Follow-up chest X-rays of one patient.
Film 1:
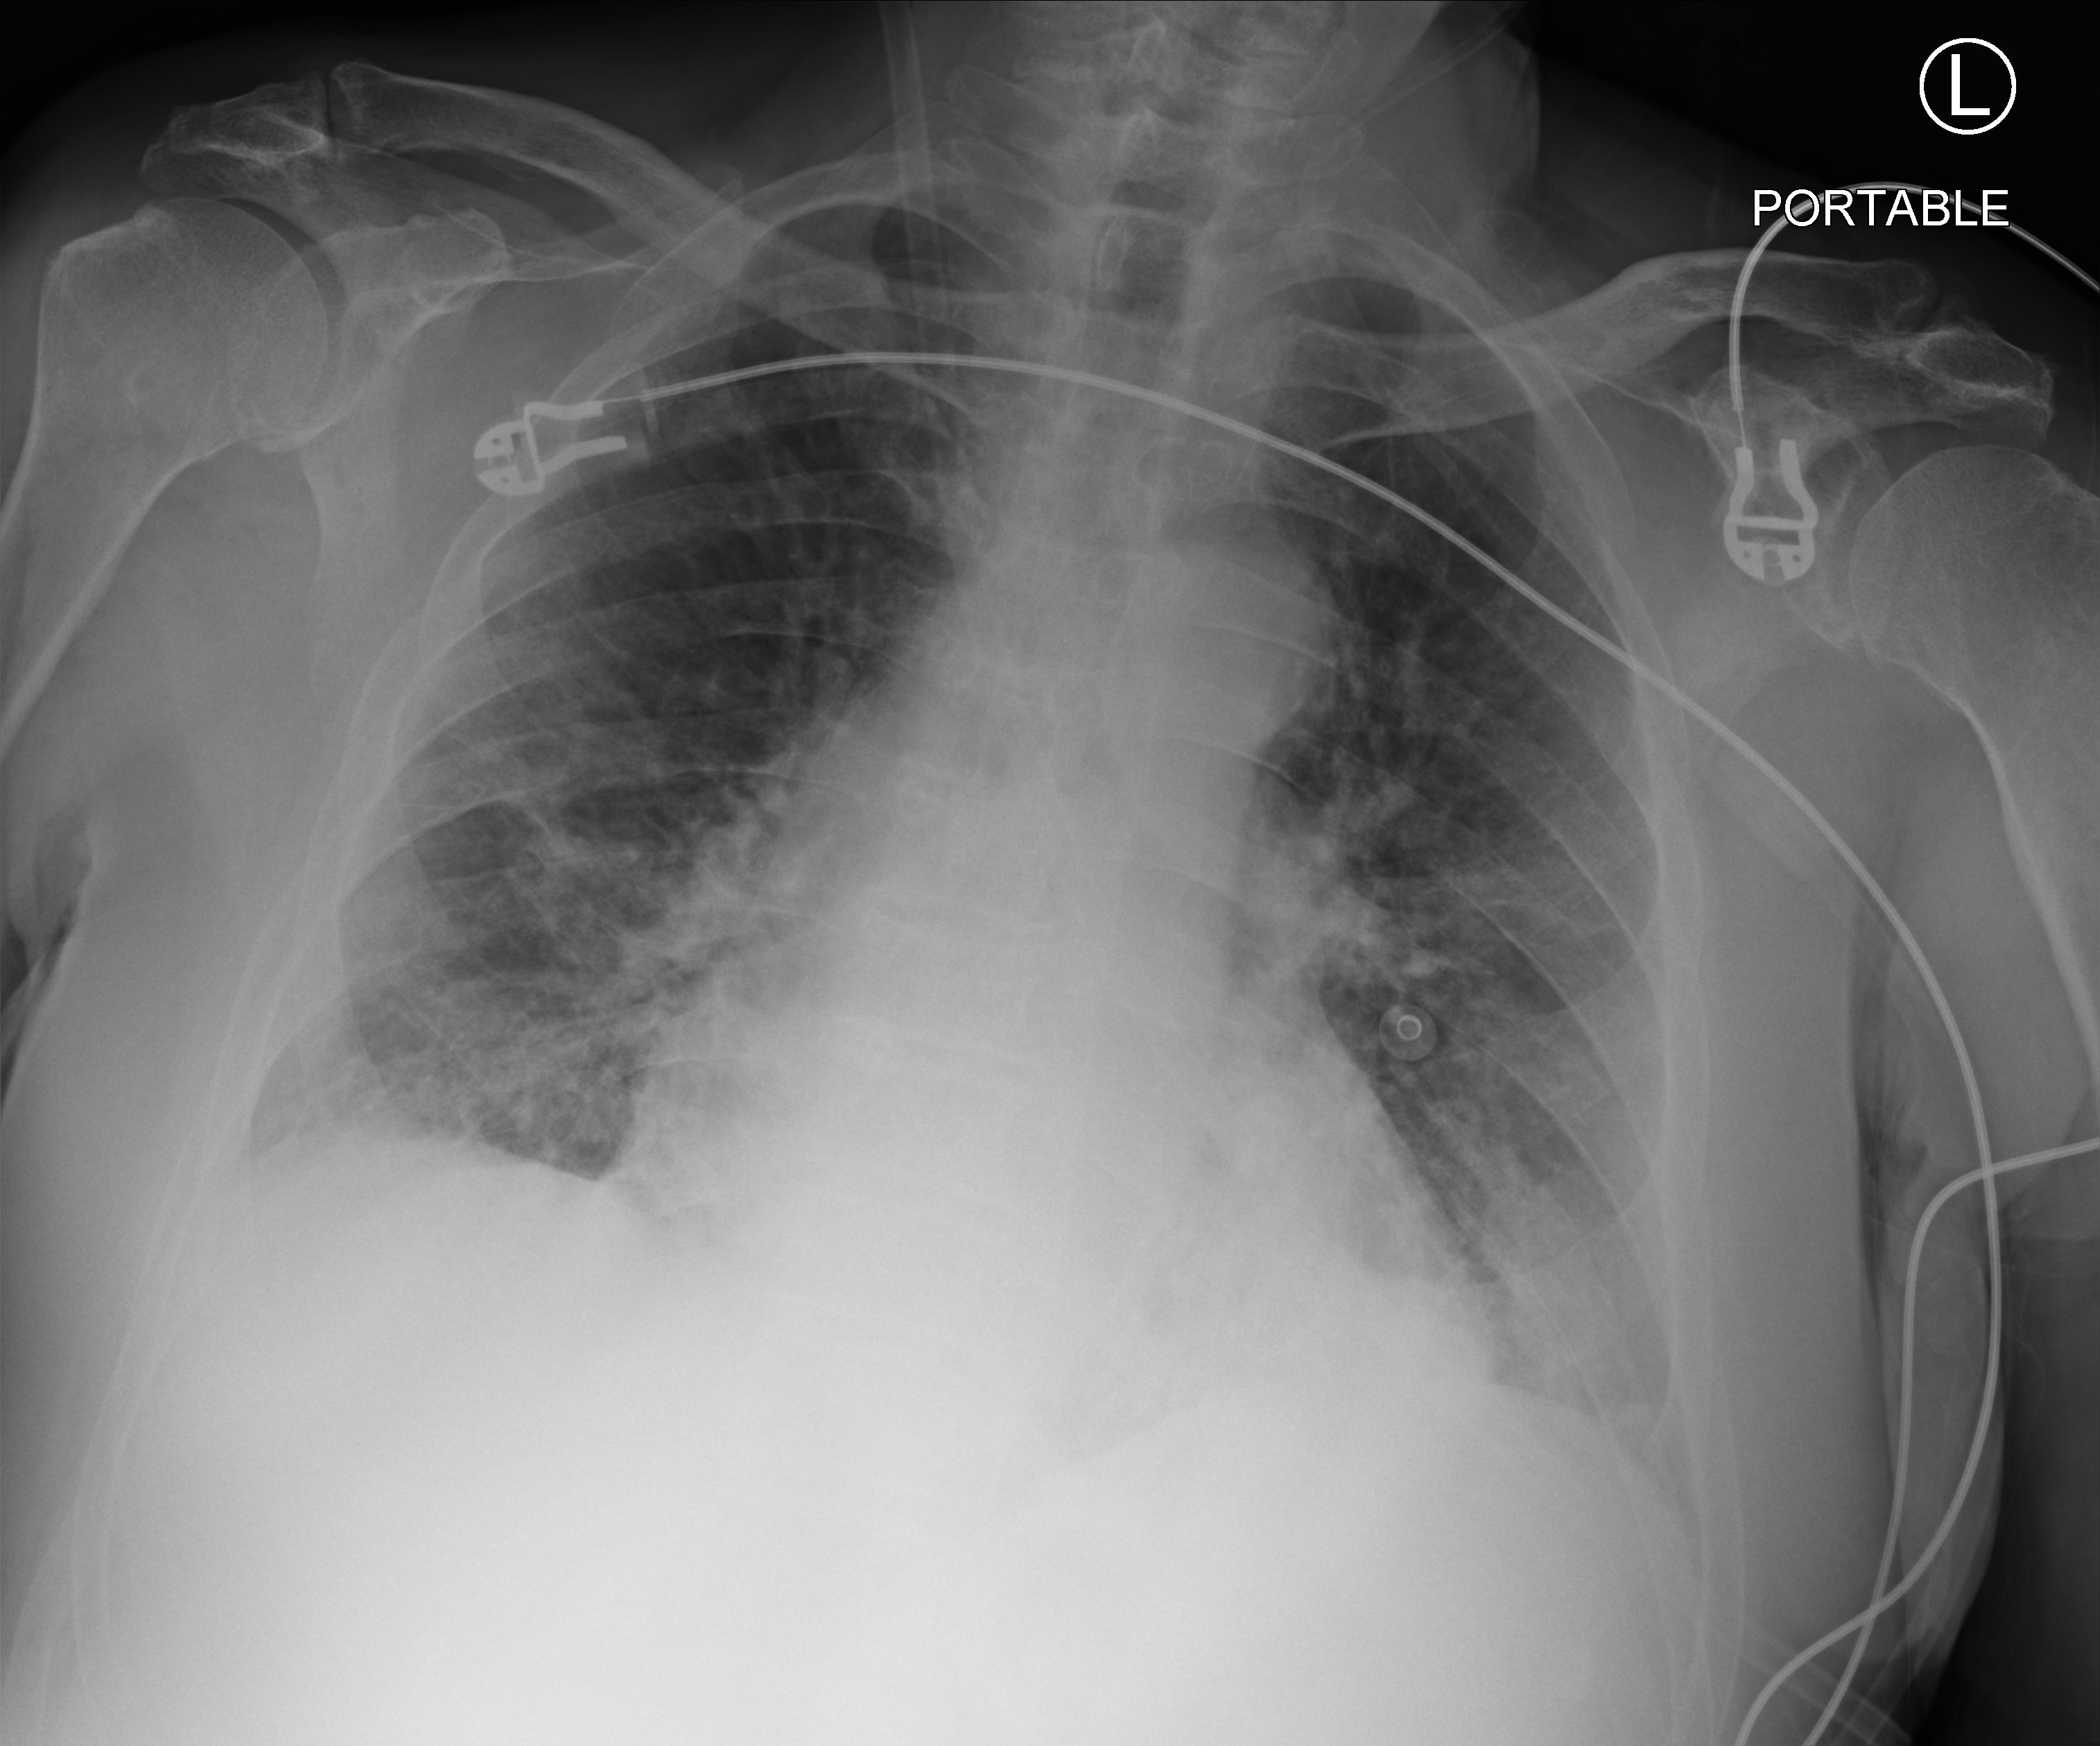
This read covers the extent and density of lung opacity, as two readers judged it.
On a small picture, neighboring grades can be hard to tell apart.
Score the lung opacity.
Right lung: one reader saw ground-glass opacity, involving 25–50%; the other saw mixed opacity, mostly ground-glass, involving 25–50%. Left lung: ground-glass opacity, involving up to 50% (readers differ).
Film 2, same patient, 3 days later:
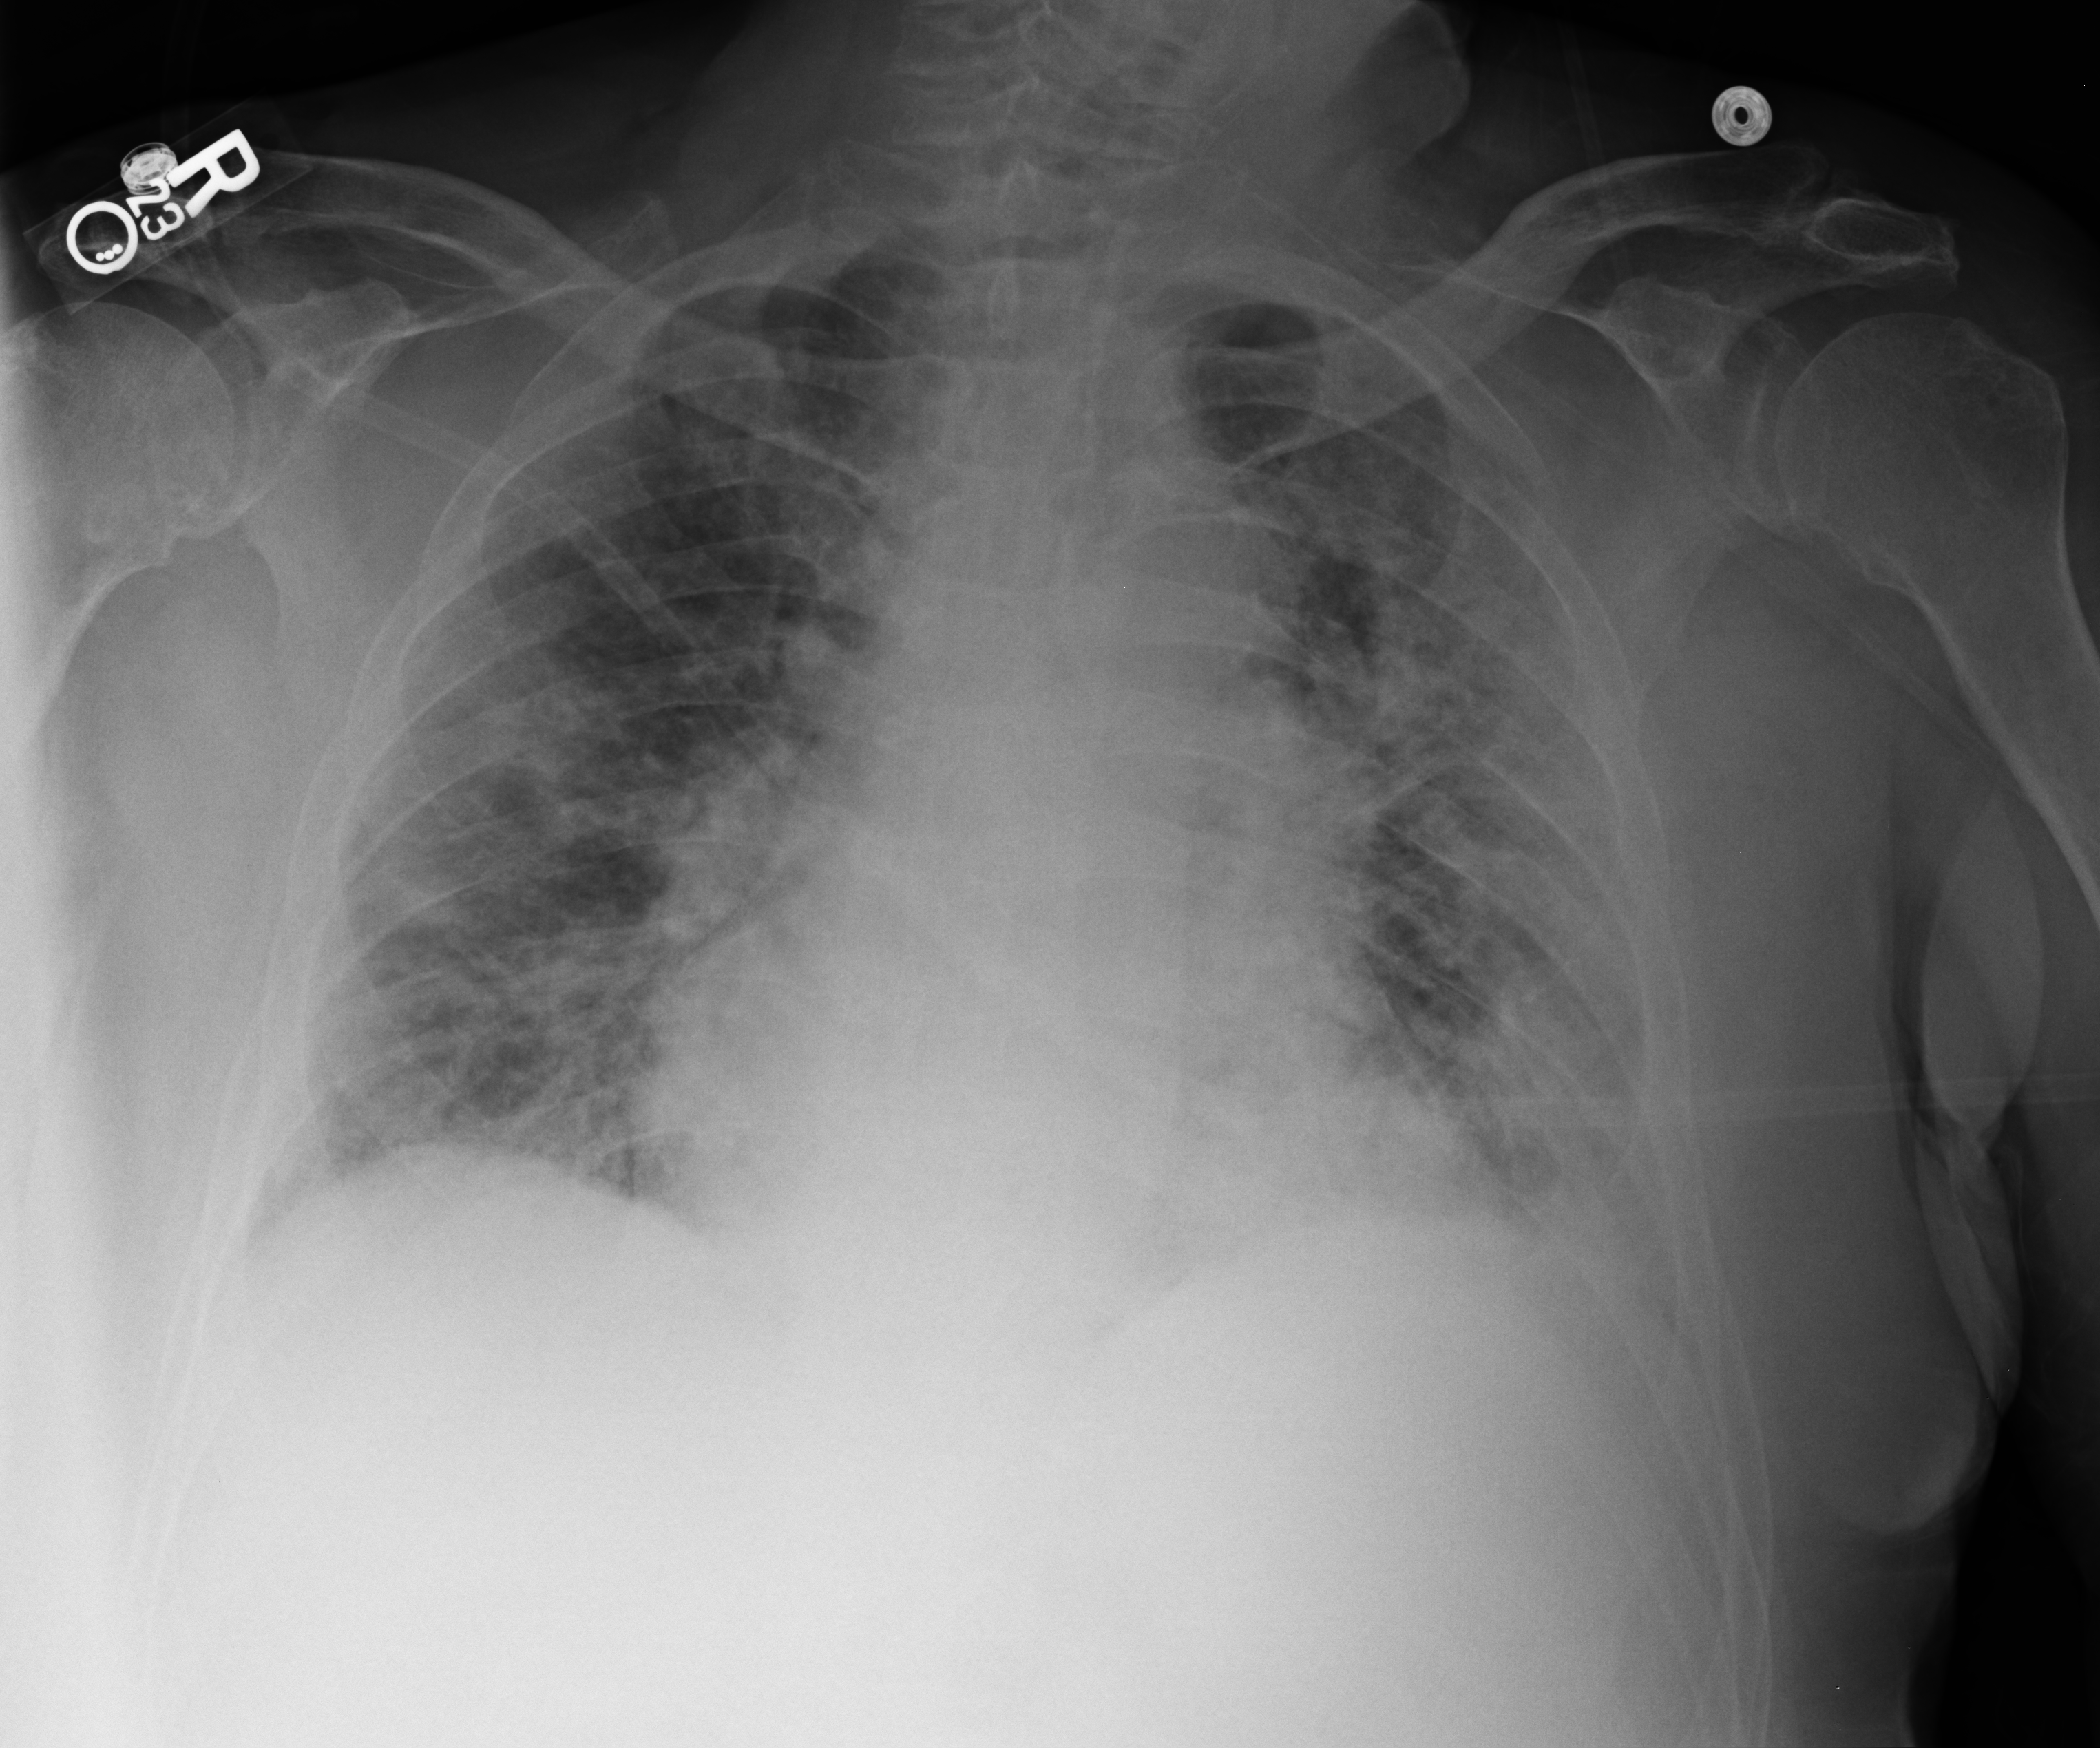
Right lung: one reader saw mixed opacity, mostly ground-glass, involving 51–75%; the other saw ground-glass opacity, involving 51–75%. Left lung: one reader saw mixed opacity, mostly consolidation, involving over 75%; the other saw mixed opacity, mostly ground-glass, involving 51–75%.
Mean total extent rose from 3.5 of 8 on the first film to 6.5 on the last.